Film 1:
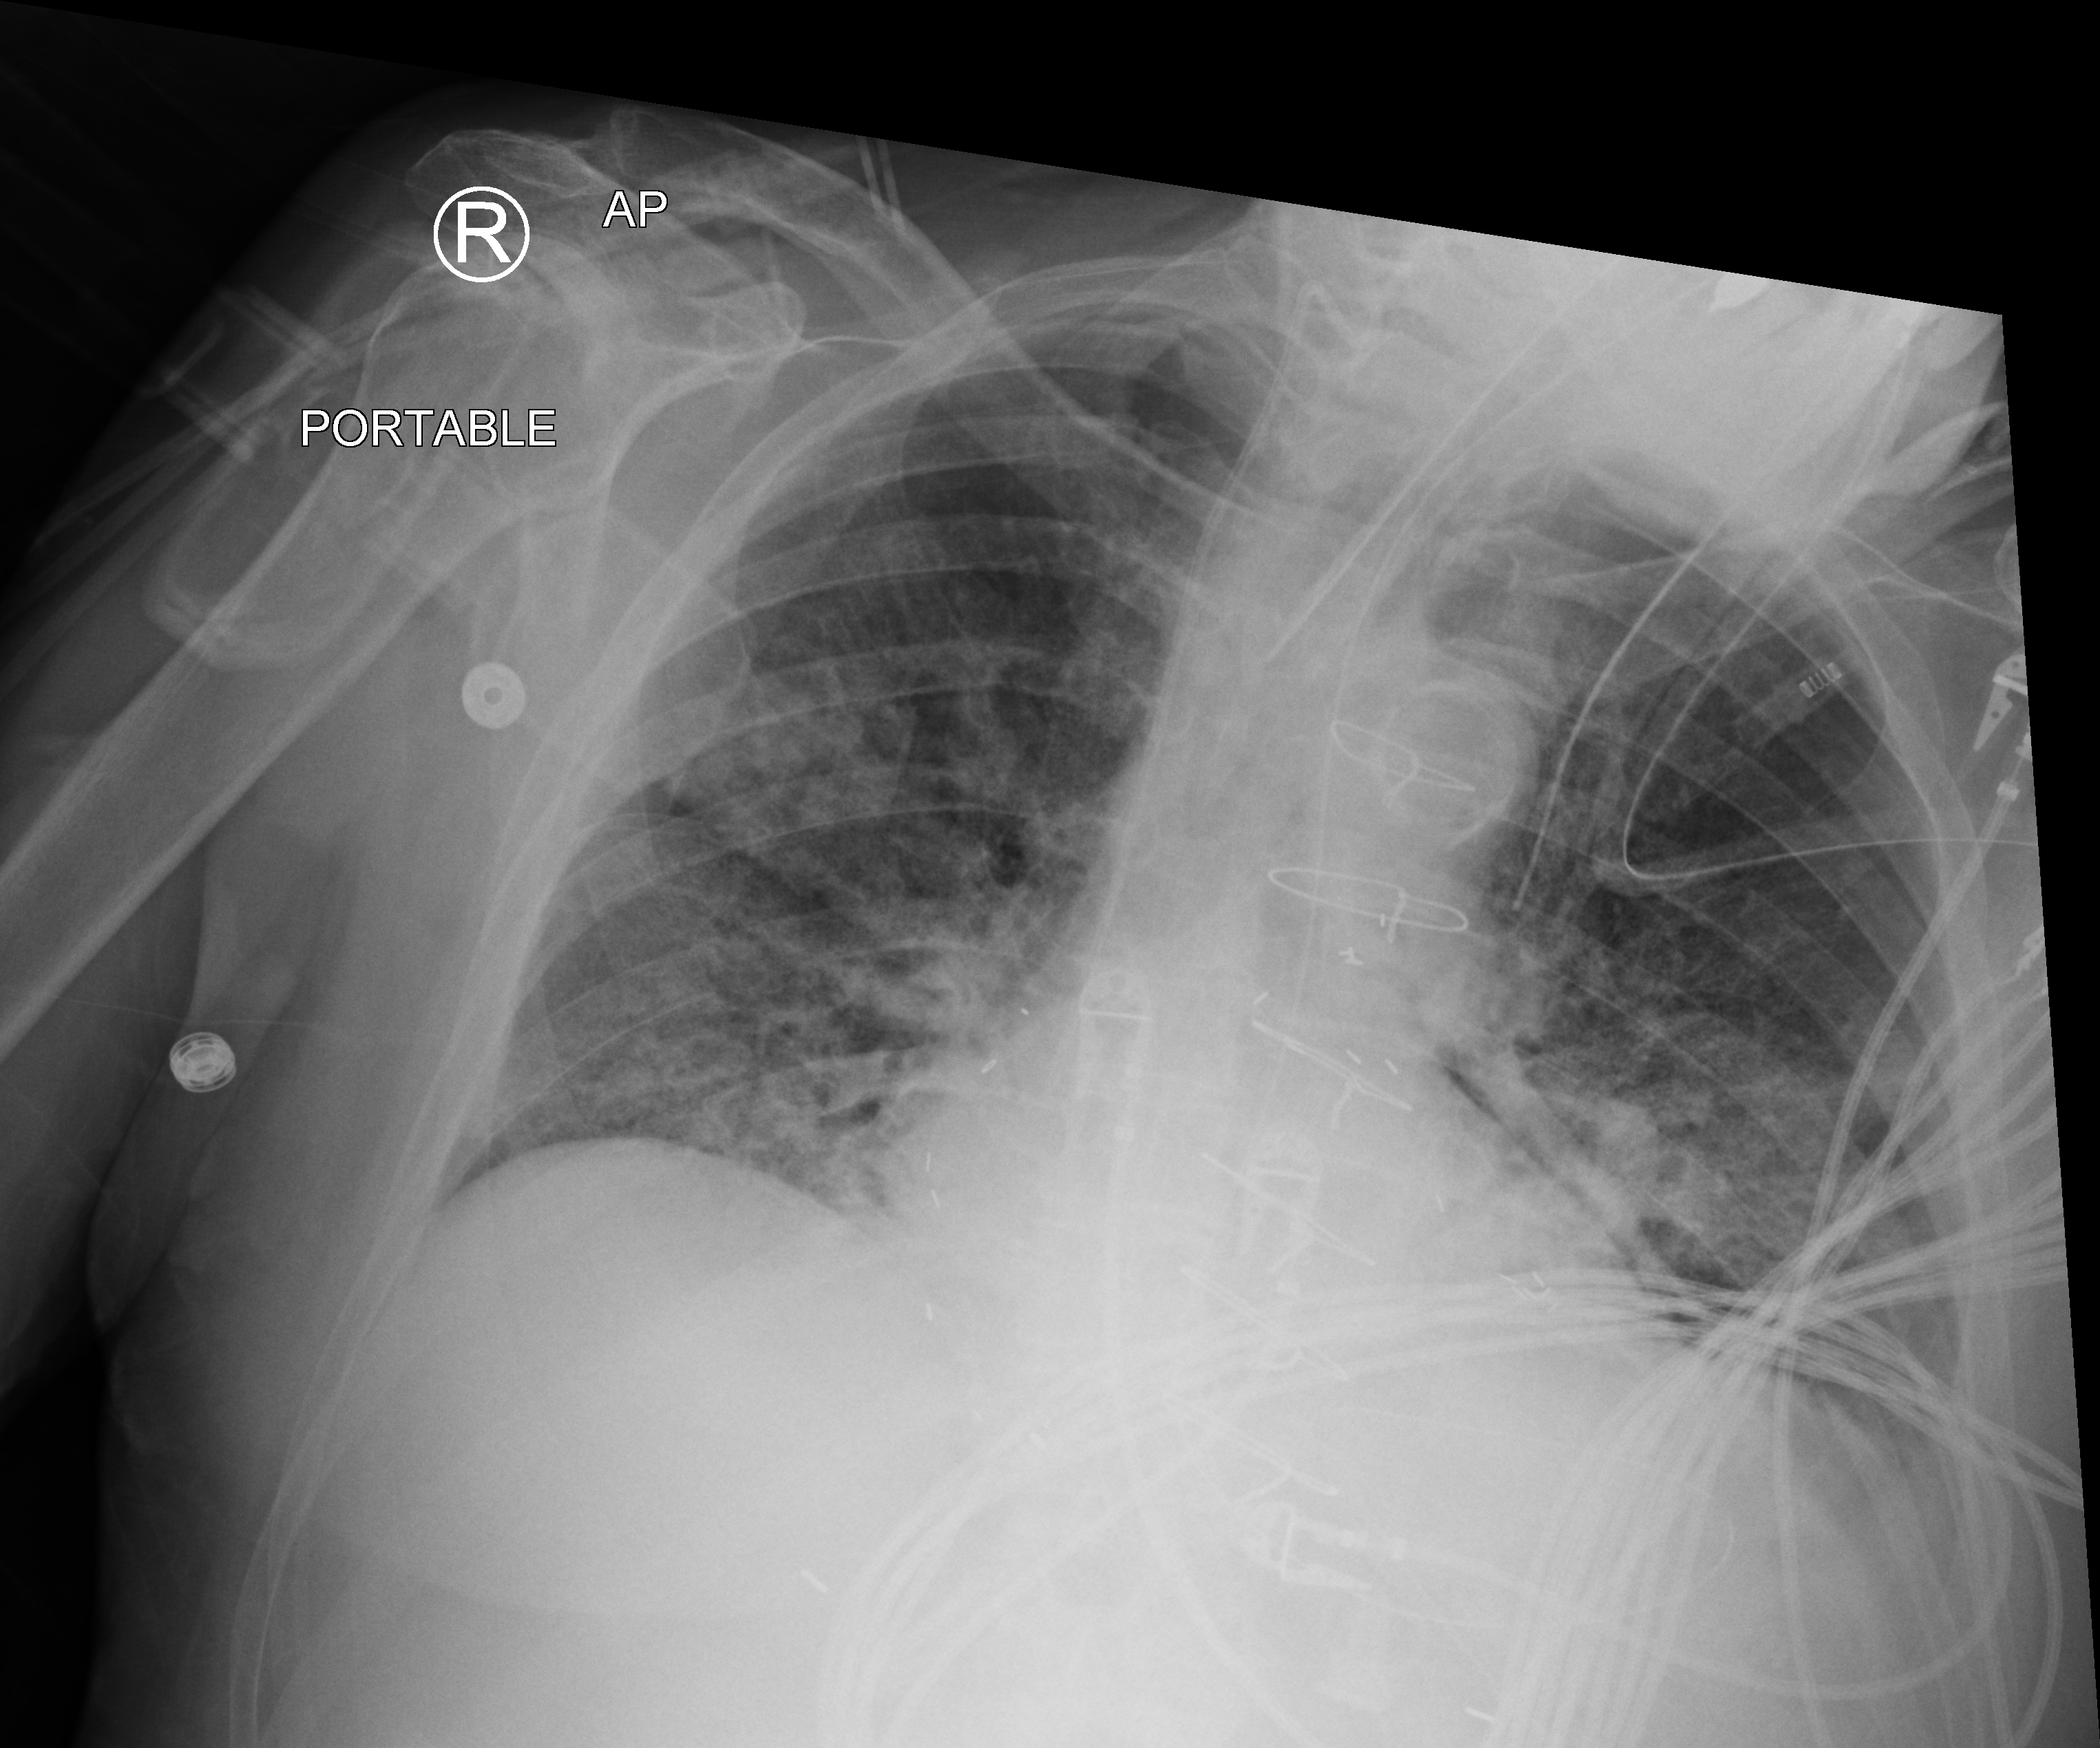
Frontal chest radiograph.
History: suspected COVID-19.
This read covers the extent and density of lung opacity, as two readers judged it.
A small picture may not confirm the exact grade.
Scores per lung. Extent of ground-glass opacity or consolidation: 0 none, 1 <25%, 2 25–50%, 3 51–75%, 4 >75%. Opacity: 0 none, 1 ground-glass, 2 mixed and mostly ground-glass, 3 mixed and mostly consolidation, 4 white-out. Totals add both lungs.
Reader 1: extent right 2, left 2 (total 4); opacity right 1, left 2 (total 3).
Reader 2: extent right 3, left 2 (total 5); opacity right 2, left 3 (total 5).
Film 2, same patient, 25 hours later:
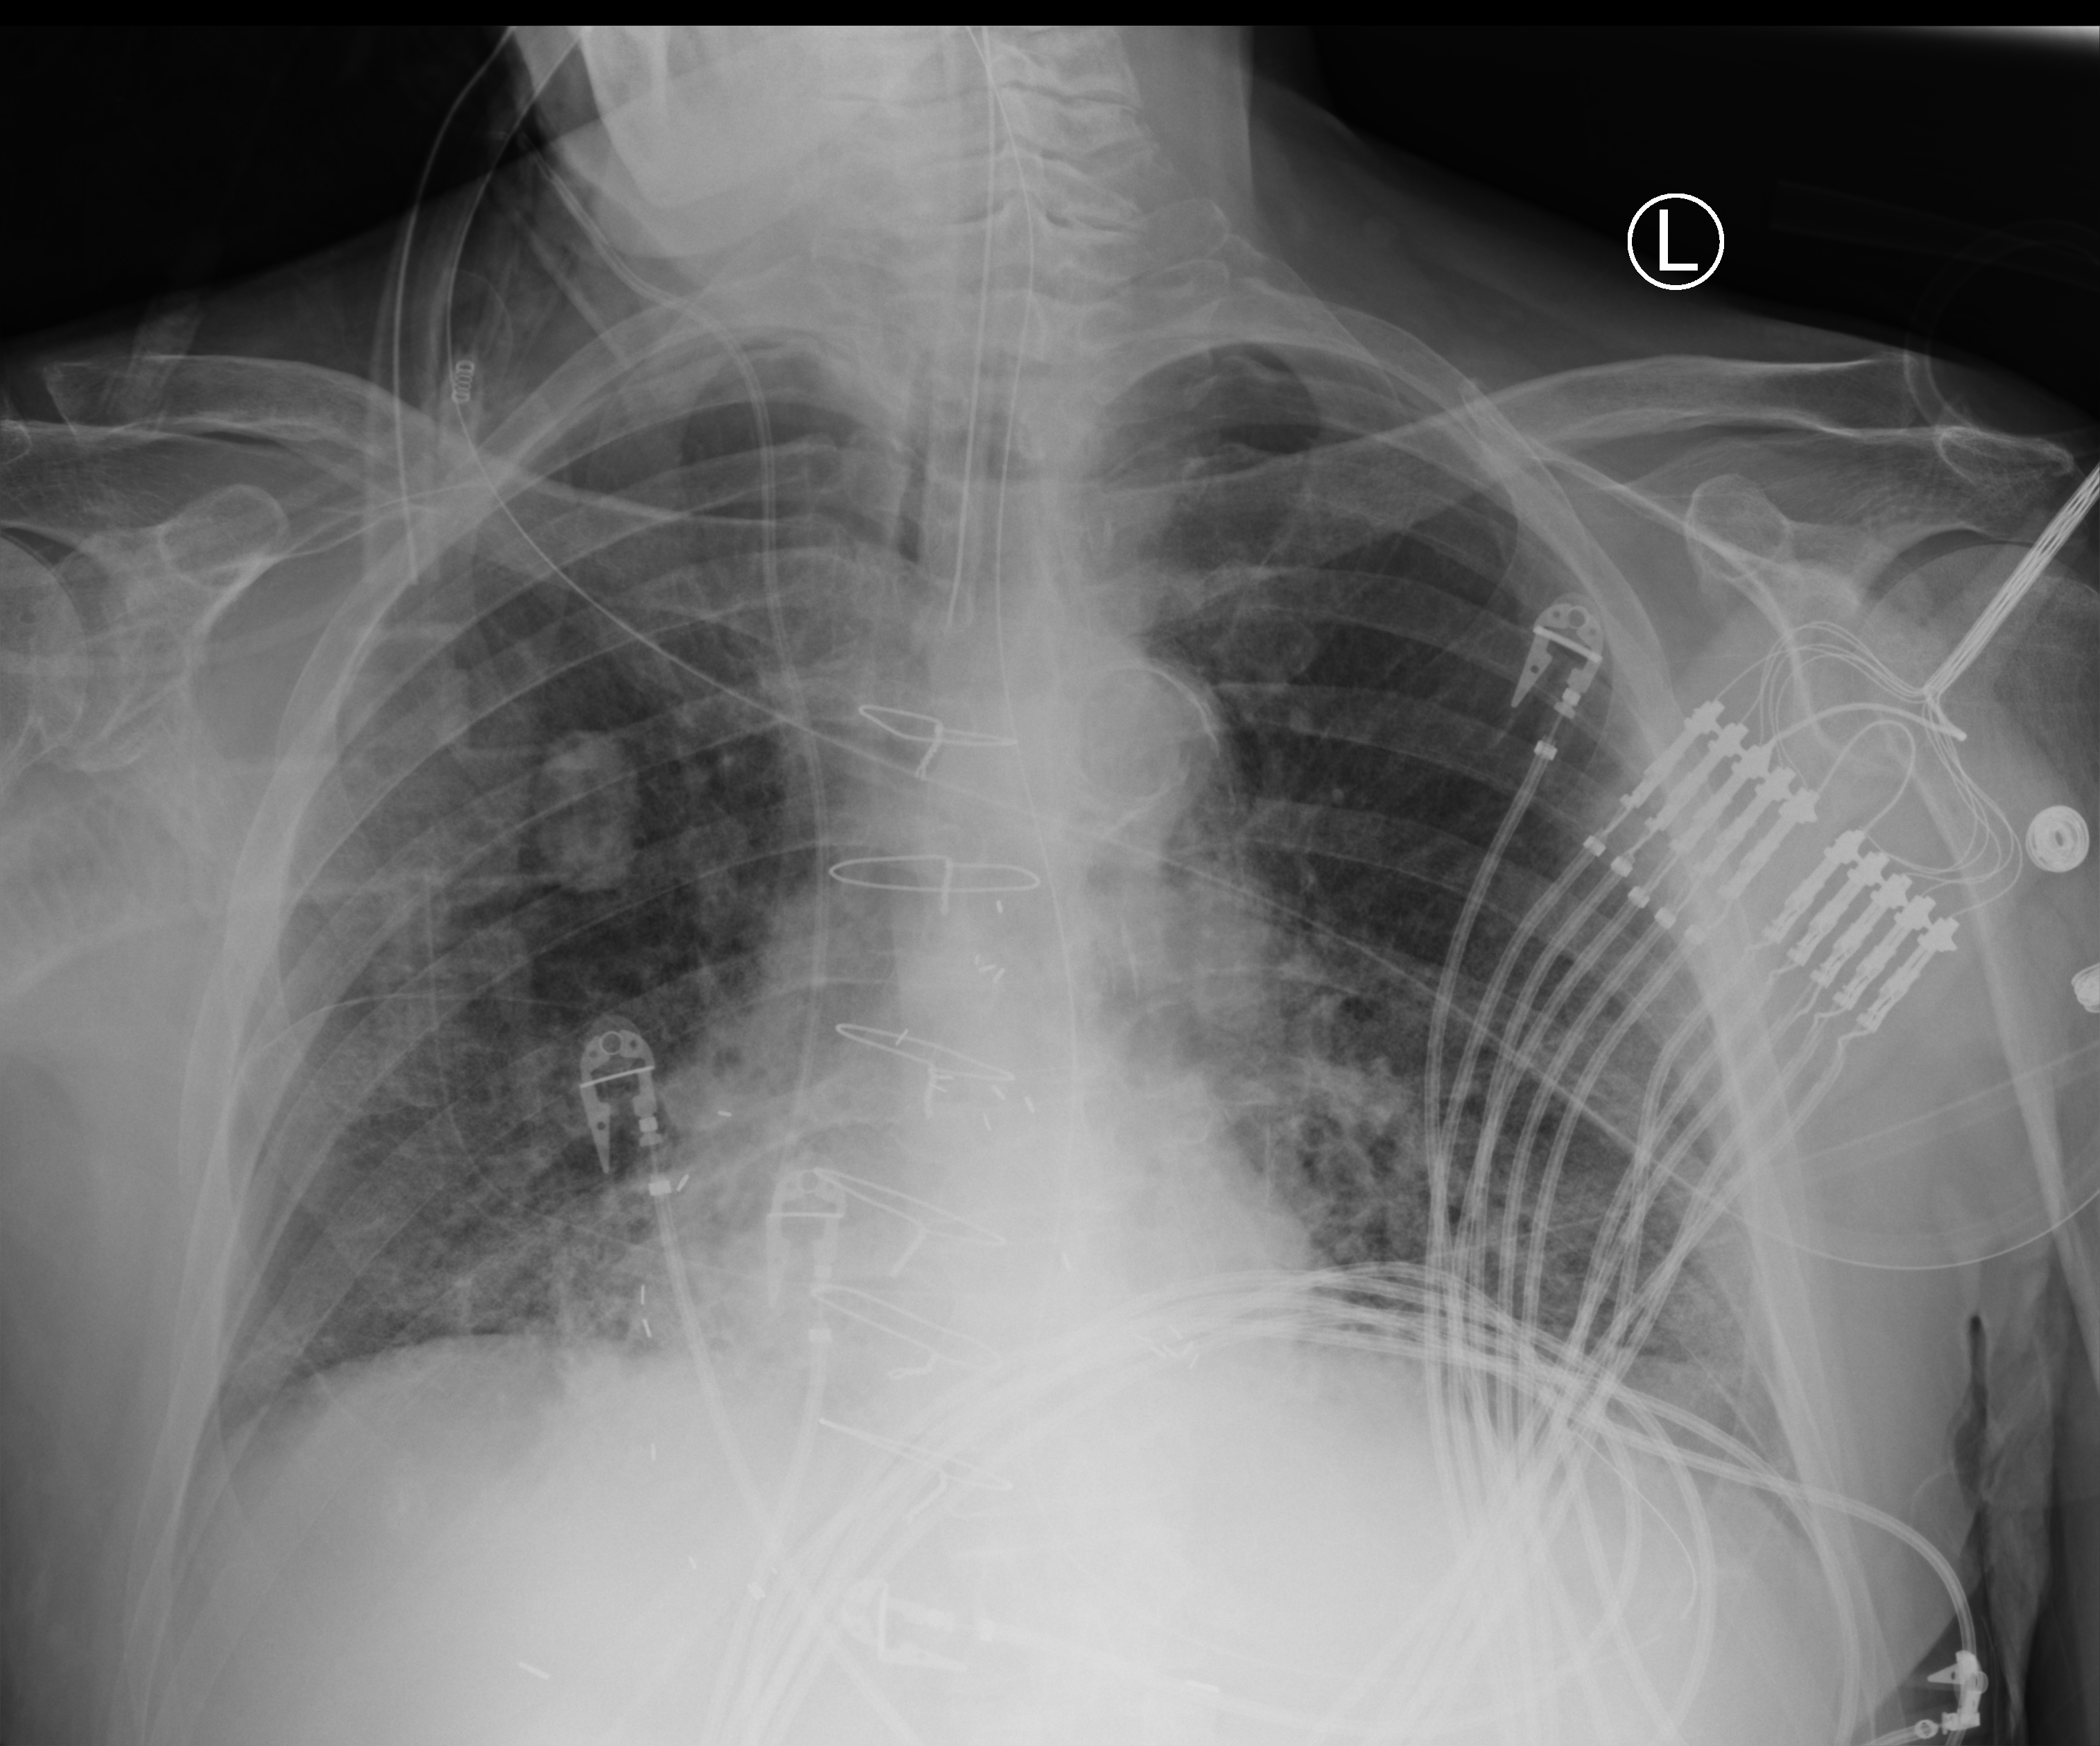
Reader 1: extent right 2, left 2 (total 4); opacity right 1, left 2 (total 3).
Reader 2: extent right 3, left 2 (total 5); opacity right 2, left 2 (total 4).
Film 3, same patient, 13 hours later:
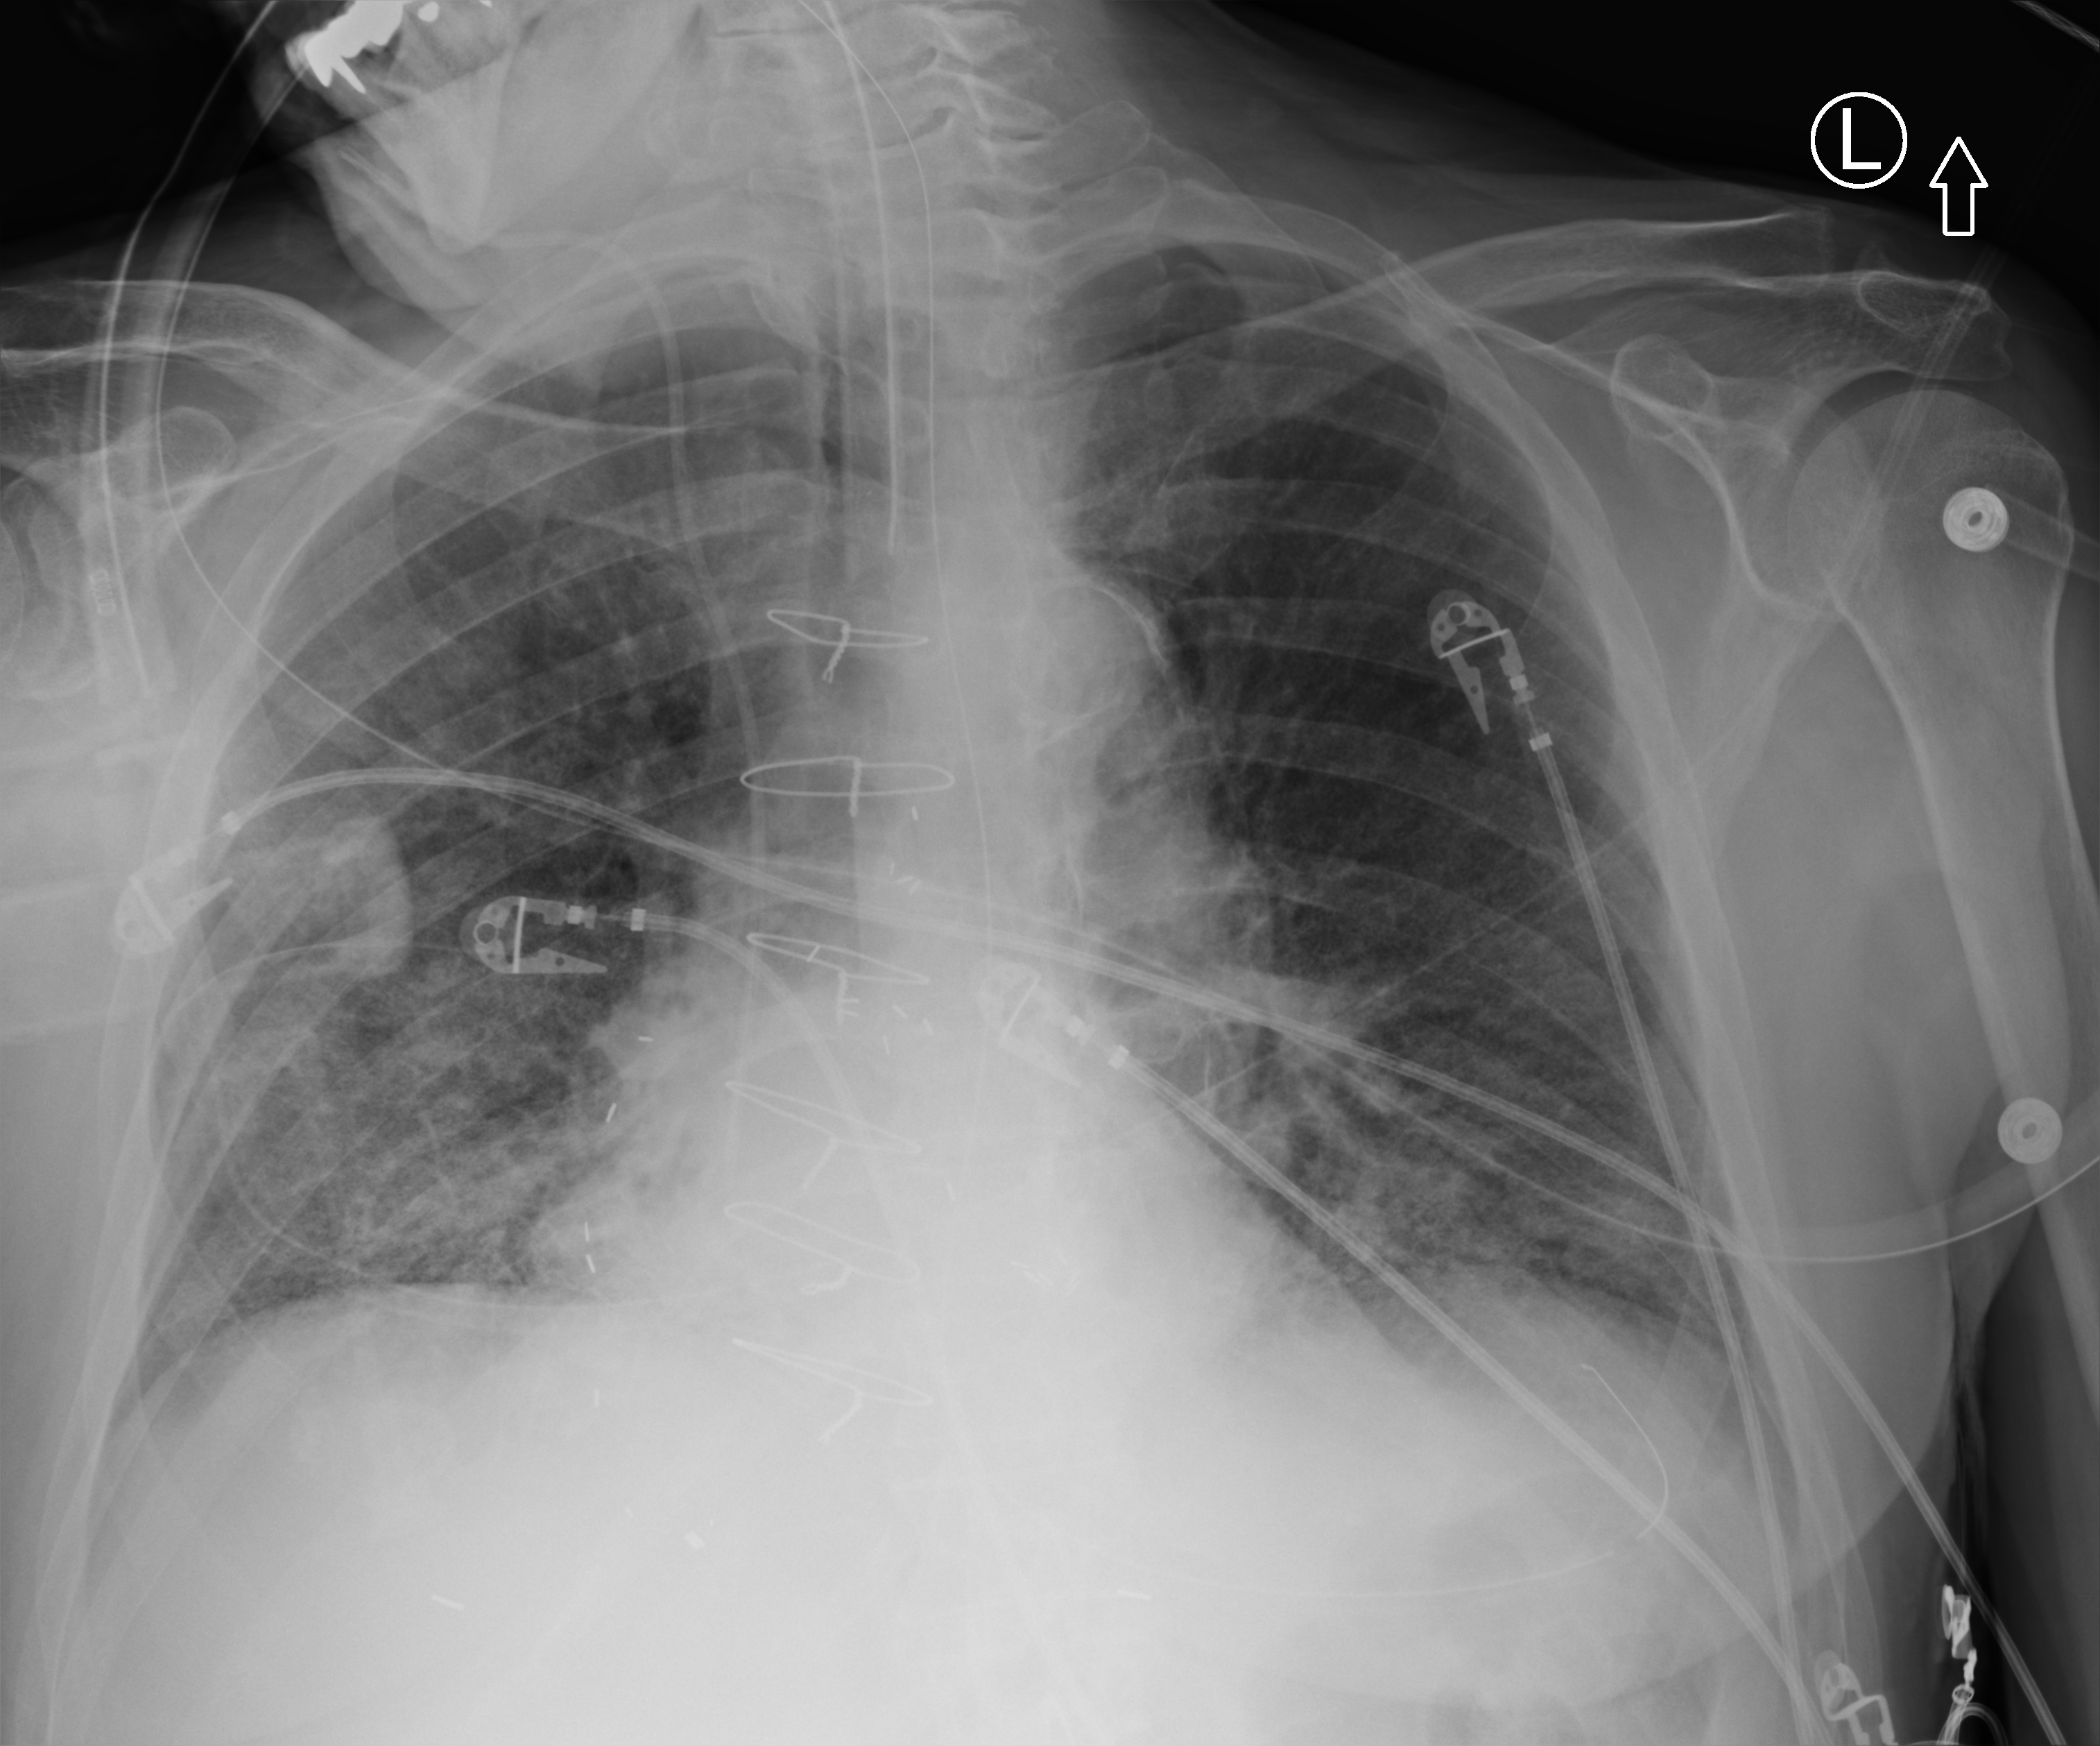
Reader 1: extent right 2, left 2 (total 4); opacity right 2, left 2 (total 4).
Reader 2: extent right 2, left 1 (total 3); opacity right 2, left 2 (total 4).
From the first film to the last, mean total extent fell from 4.5 to 3.5 of 8.